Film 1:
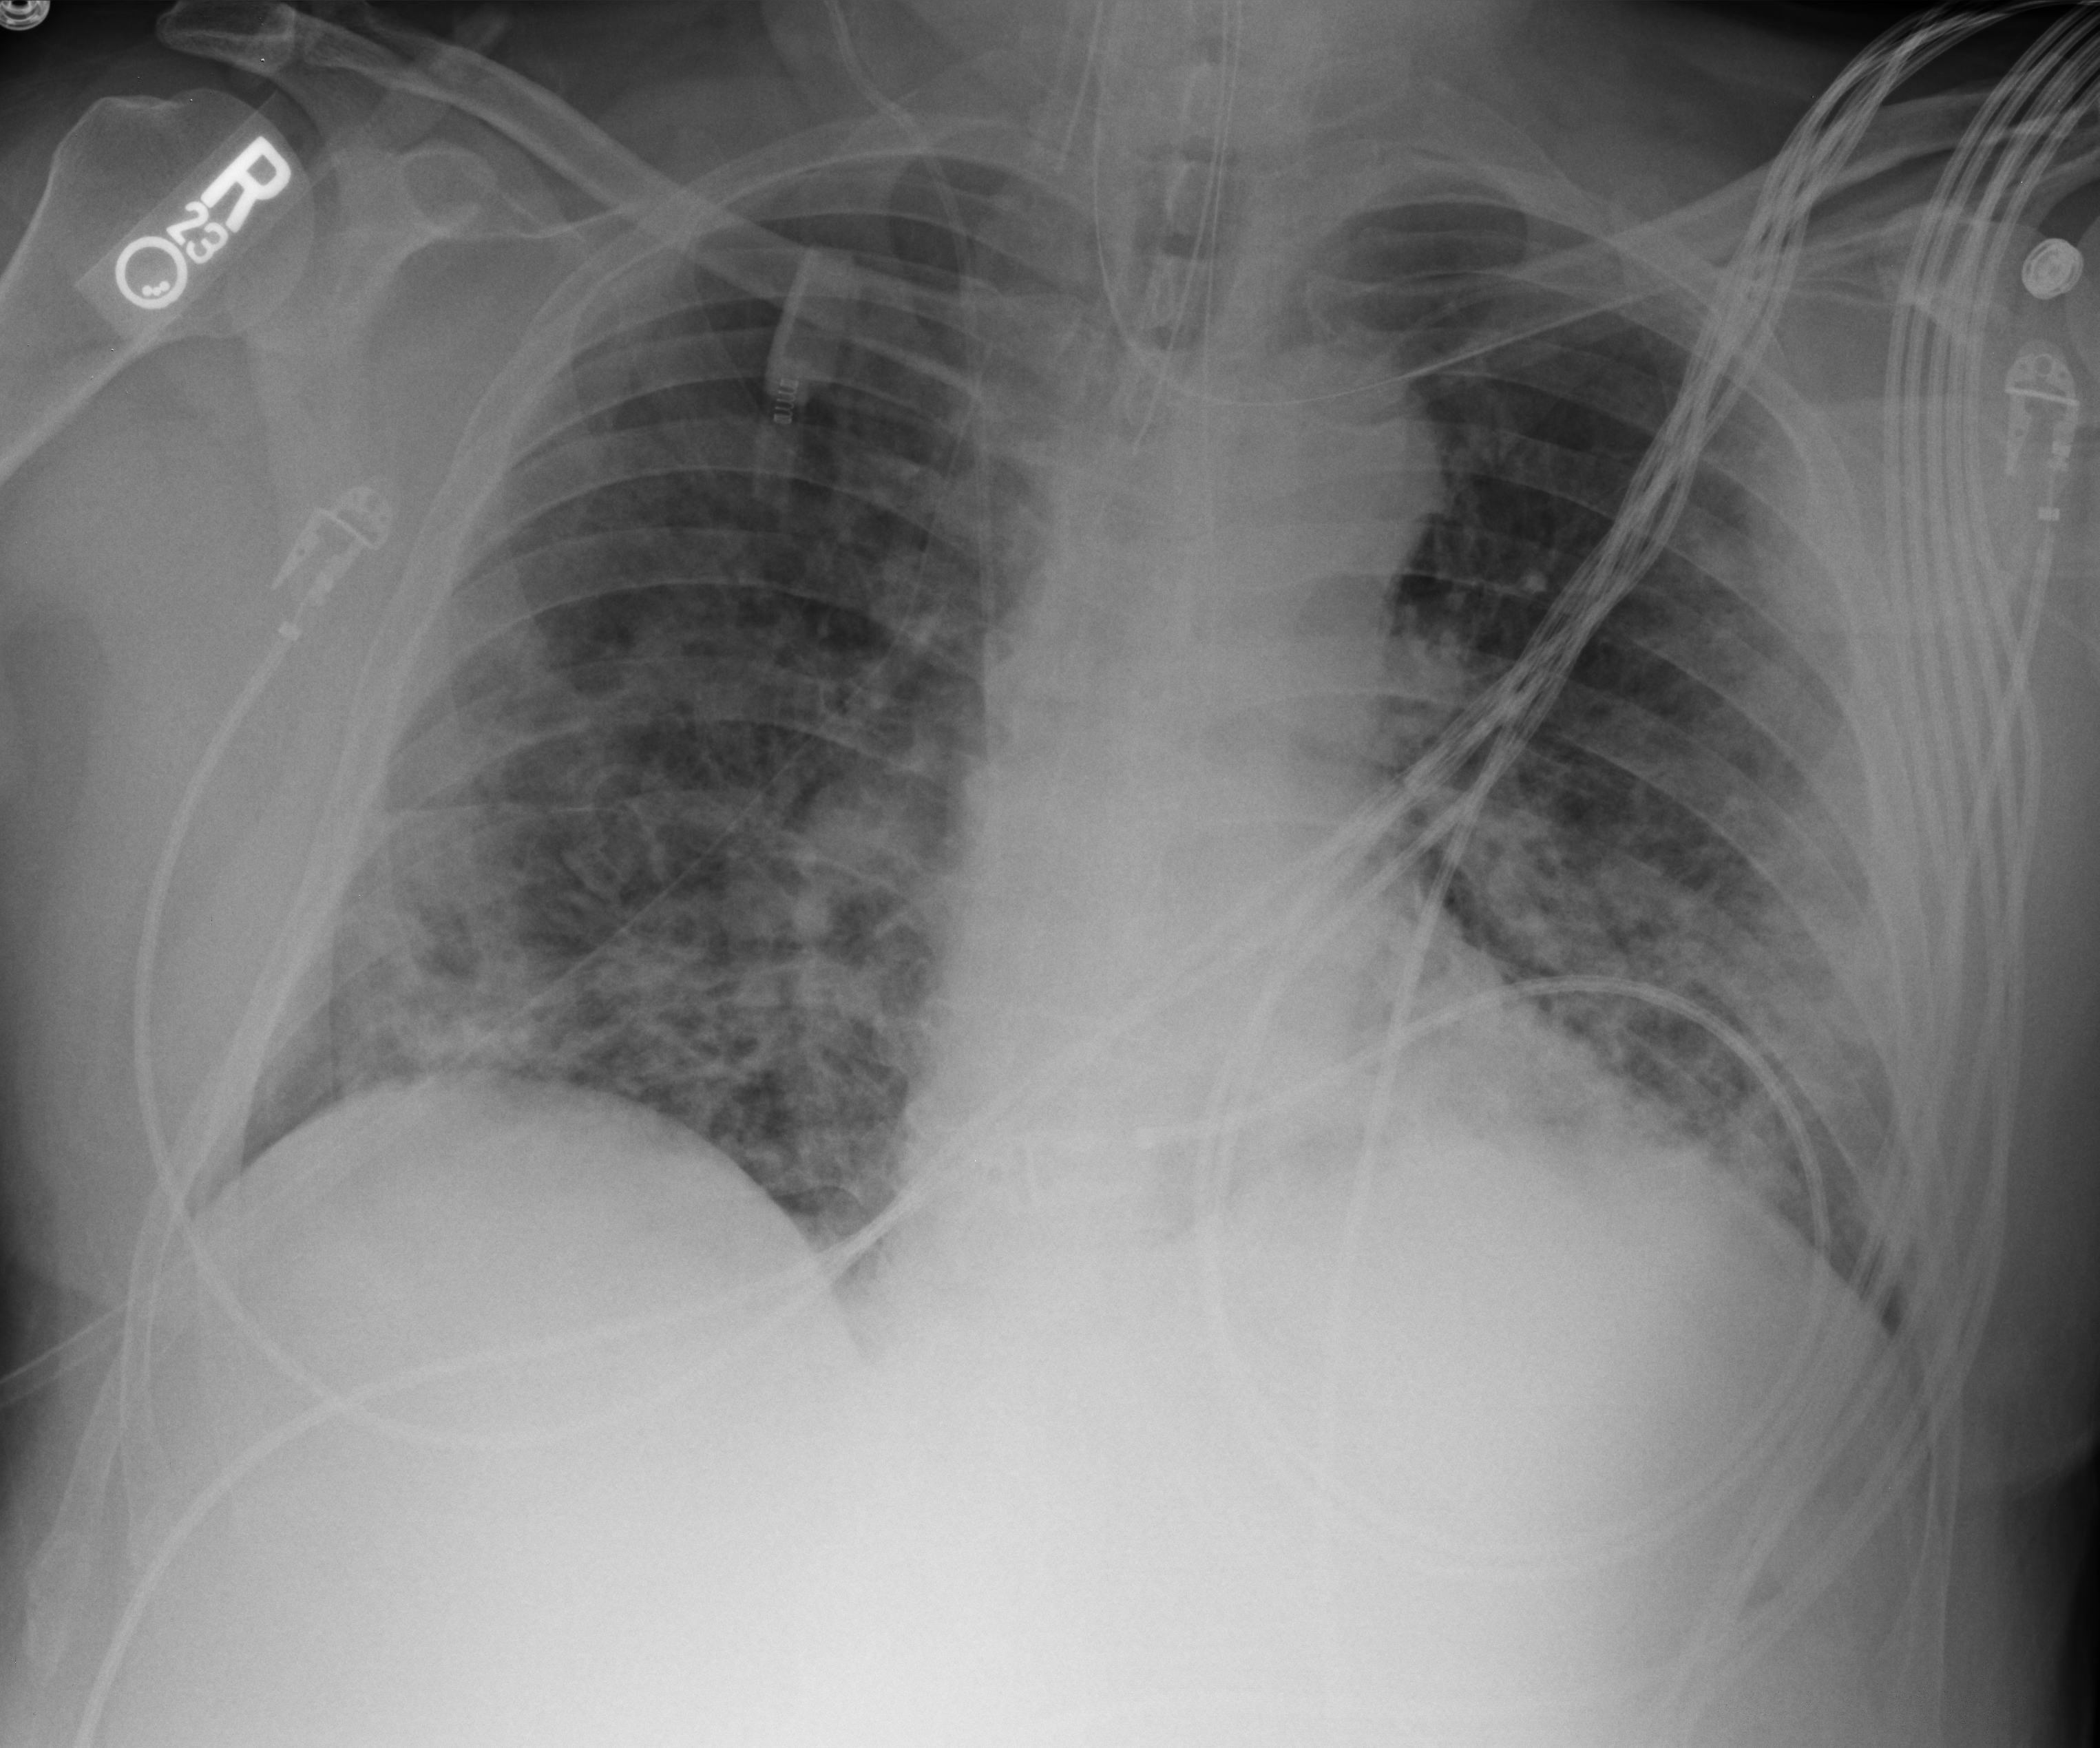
Frontal chest film.
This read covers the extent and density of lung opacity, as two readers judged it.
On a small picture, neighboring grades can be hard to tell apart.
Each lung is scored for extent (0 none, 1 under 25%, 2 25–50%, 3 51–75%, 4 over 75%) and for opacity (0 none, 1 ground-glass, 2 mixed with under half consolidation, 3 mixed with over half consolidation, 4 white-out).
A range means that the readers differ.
Right lung extent 3–4, opacity 2; left lung extent 3, opacity 2. Mean totals: extent 6.5 of 8, opacity 4 of 8.
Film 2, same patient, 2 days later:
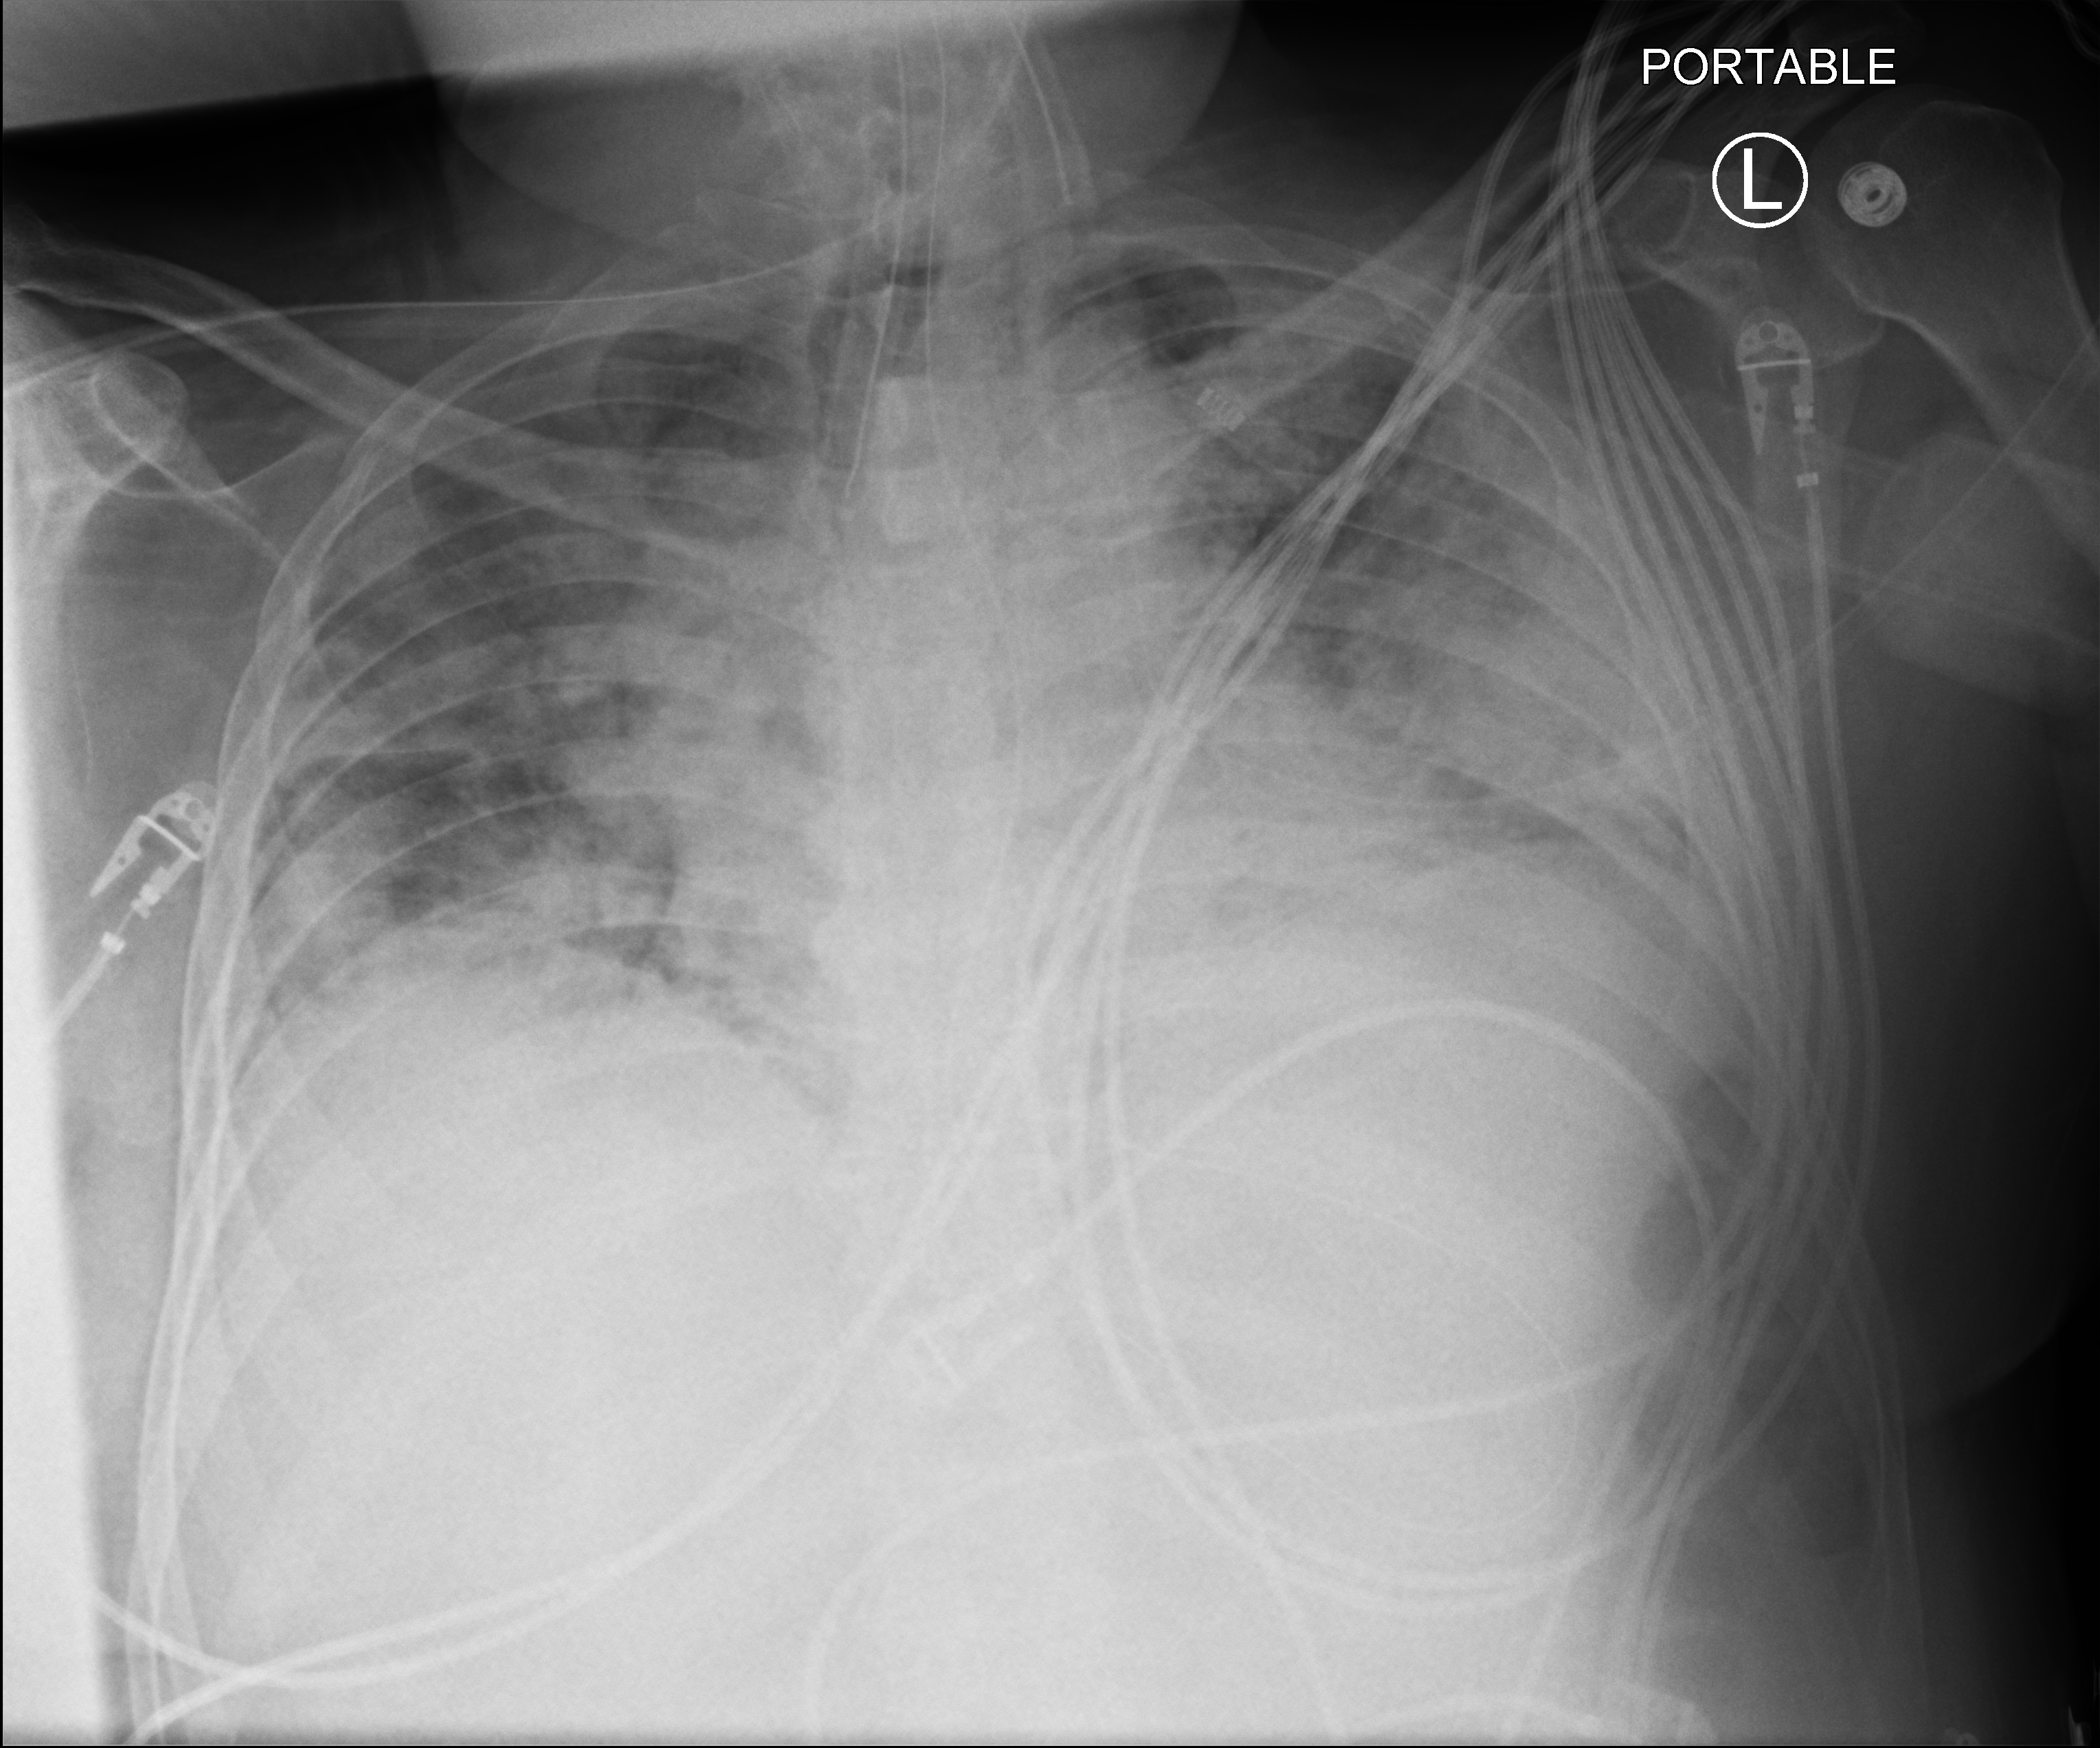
Right lung extent 3–4, opacity 2; left lung extent 3–4, opacity 3. Mean totals: extent 7 of 8, opacity 5 of 8.
From the first film to the last, mean total extent rose from 6.5 to 7 of 8.